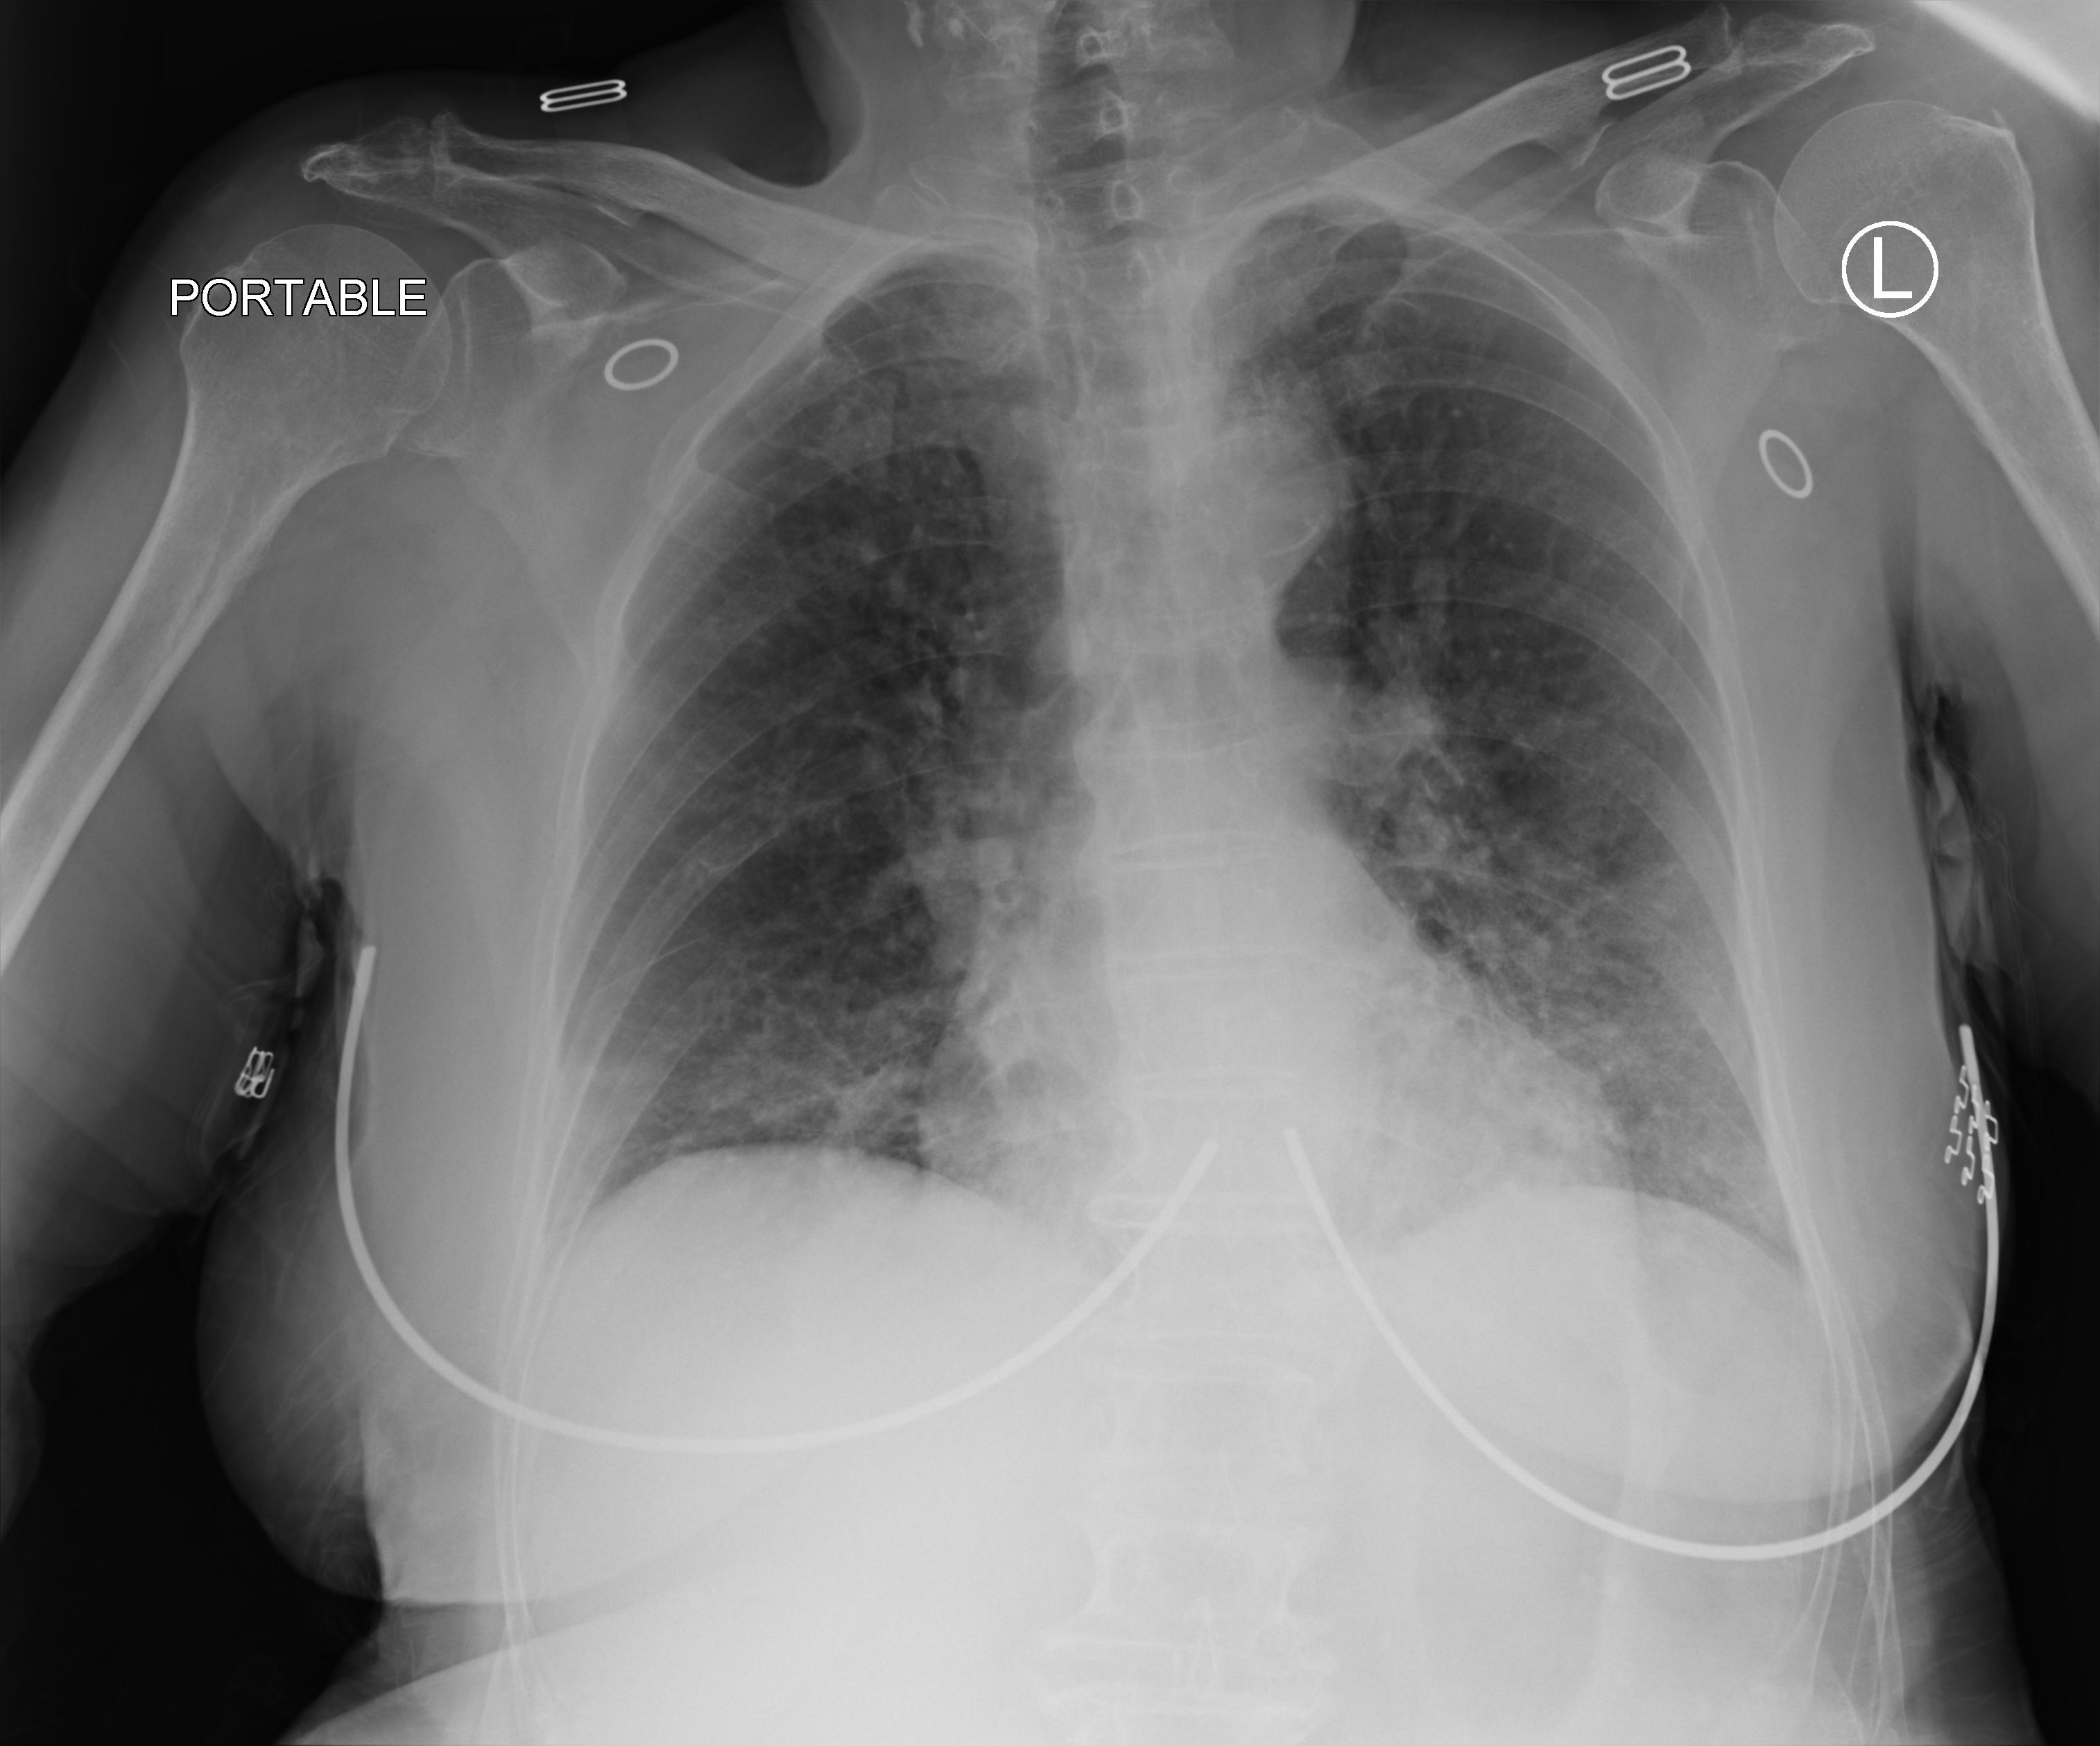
Chest X-ray, frontal view.
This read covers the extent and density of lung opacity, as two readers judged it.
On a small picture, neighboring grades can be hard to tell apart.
Right lung: one reader saw ground-glass opacity, involving under 25%; the other saw mixed opacity, mostly ground-glass, involving under 25%. Left lung: one reader saw ground-glass opacity, involving 25–50%; the other saw mixed opacity, mostly ground-glass, involving 25–50%.